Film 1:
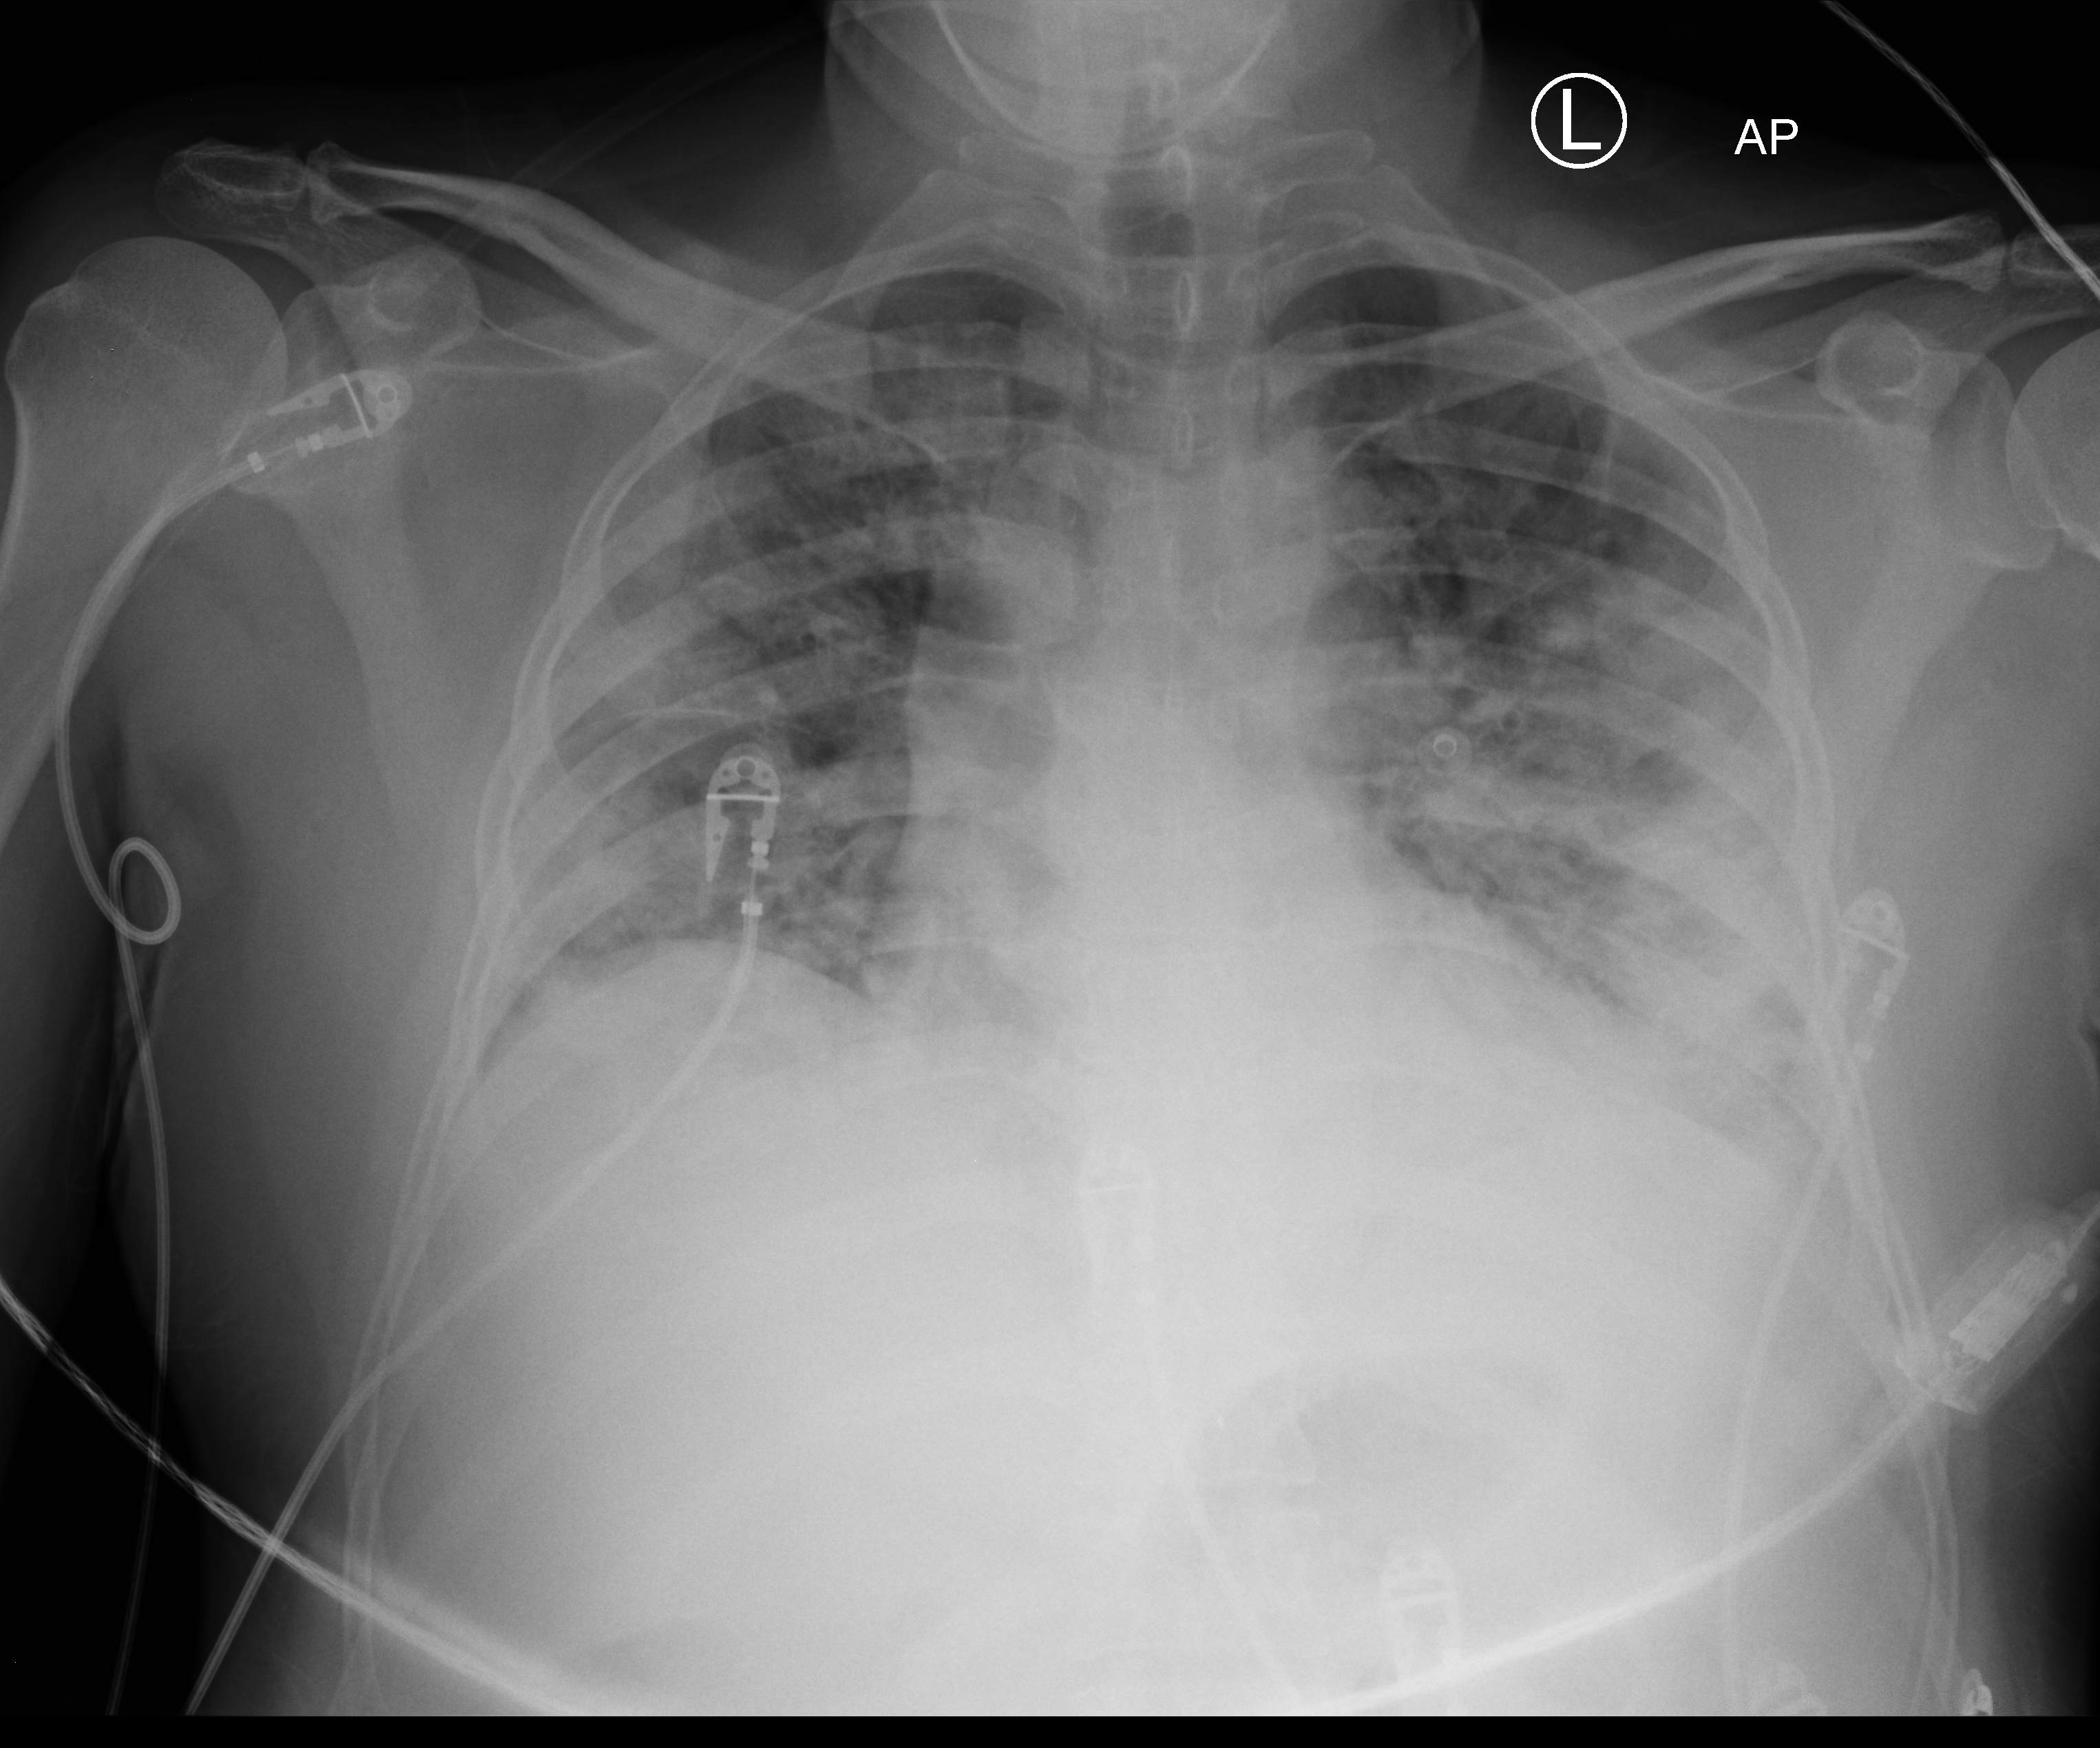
Chest X-ray, frontal view.
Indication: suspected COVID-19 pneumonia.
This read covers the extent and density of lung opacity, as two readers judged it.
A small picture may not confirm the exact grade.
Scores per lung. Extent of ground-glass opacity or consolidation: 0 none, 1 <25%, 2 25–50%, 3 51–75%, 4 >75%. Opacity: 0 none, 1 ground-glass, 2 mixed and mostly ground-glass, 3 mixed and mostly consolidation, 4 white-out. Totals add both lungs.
{"reads": [{"right_extent": 4, "right_opacity": 3, "left_extent": 4, "left_opacity": 3}, {"right_extent": 4, "right_opacity": 2, "left_extent": 3, "left_opacity": 3}]}
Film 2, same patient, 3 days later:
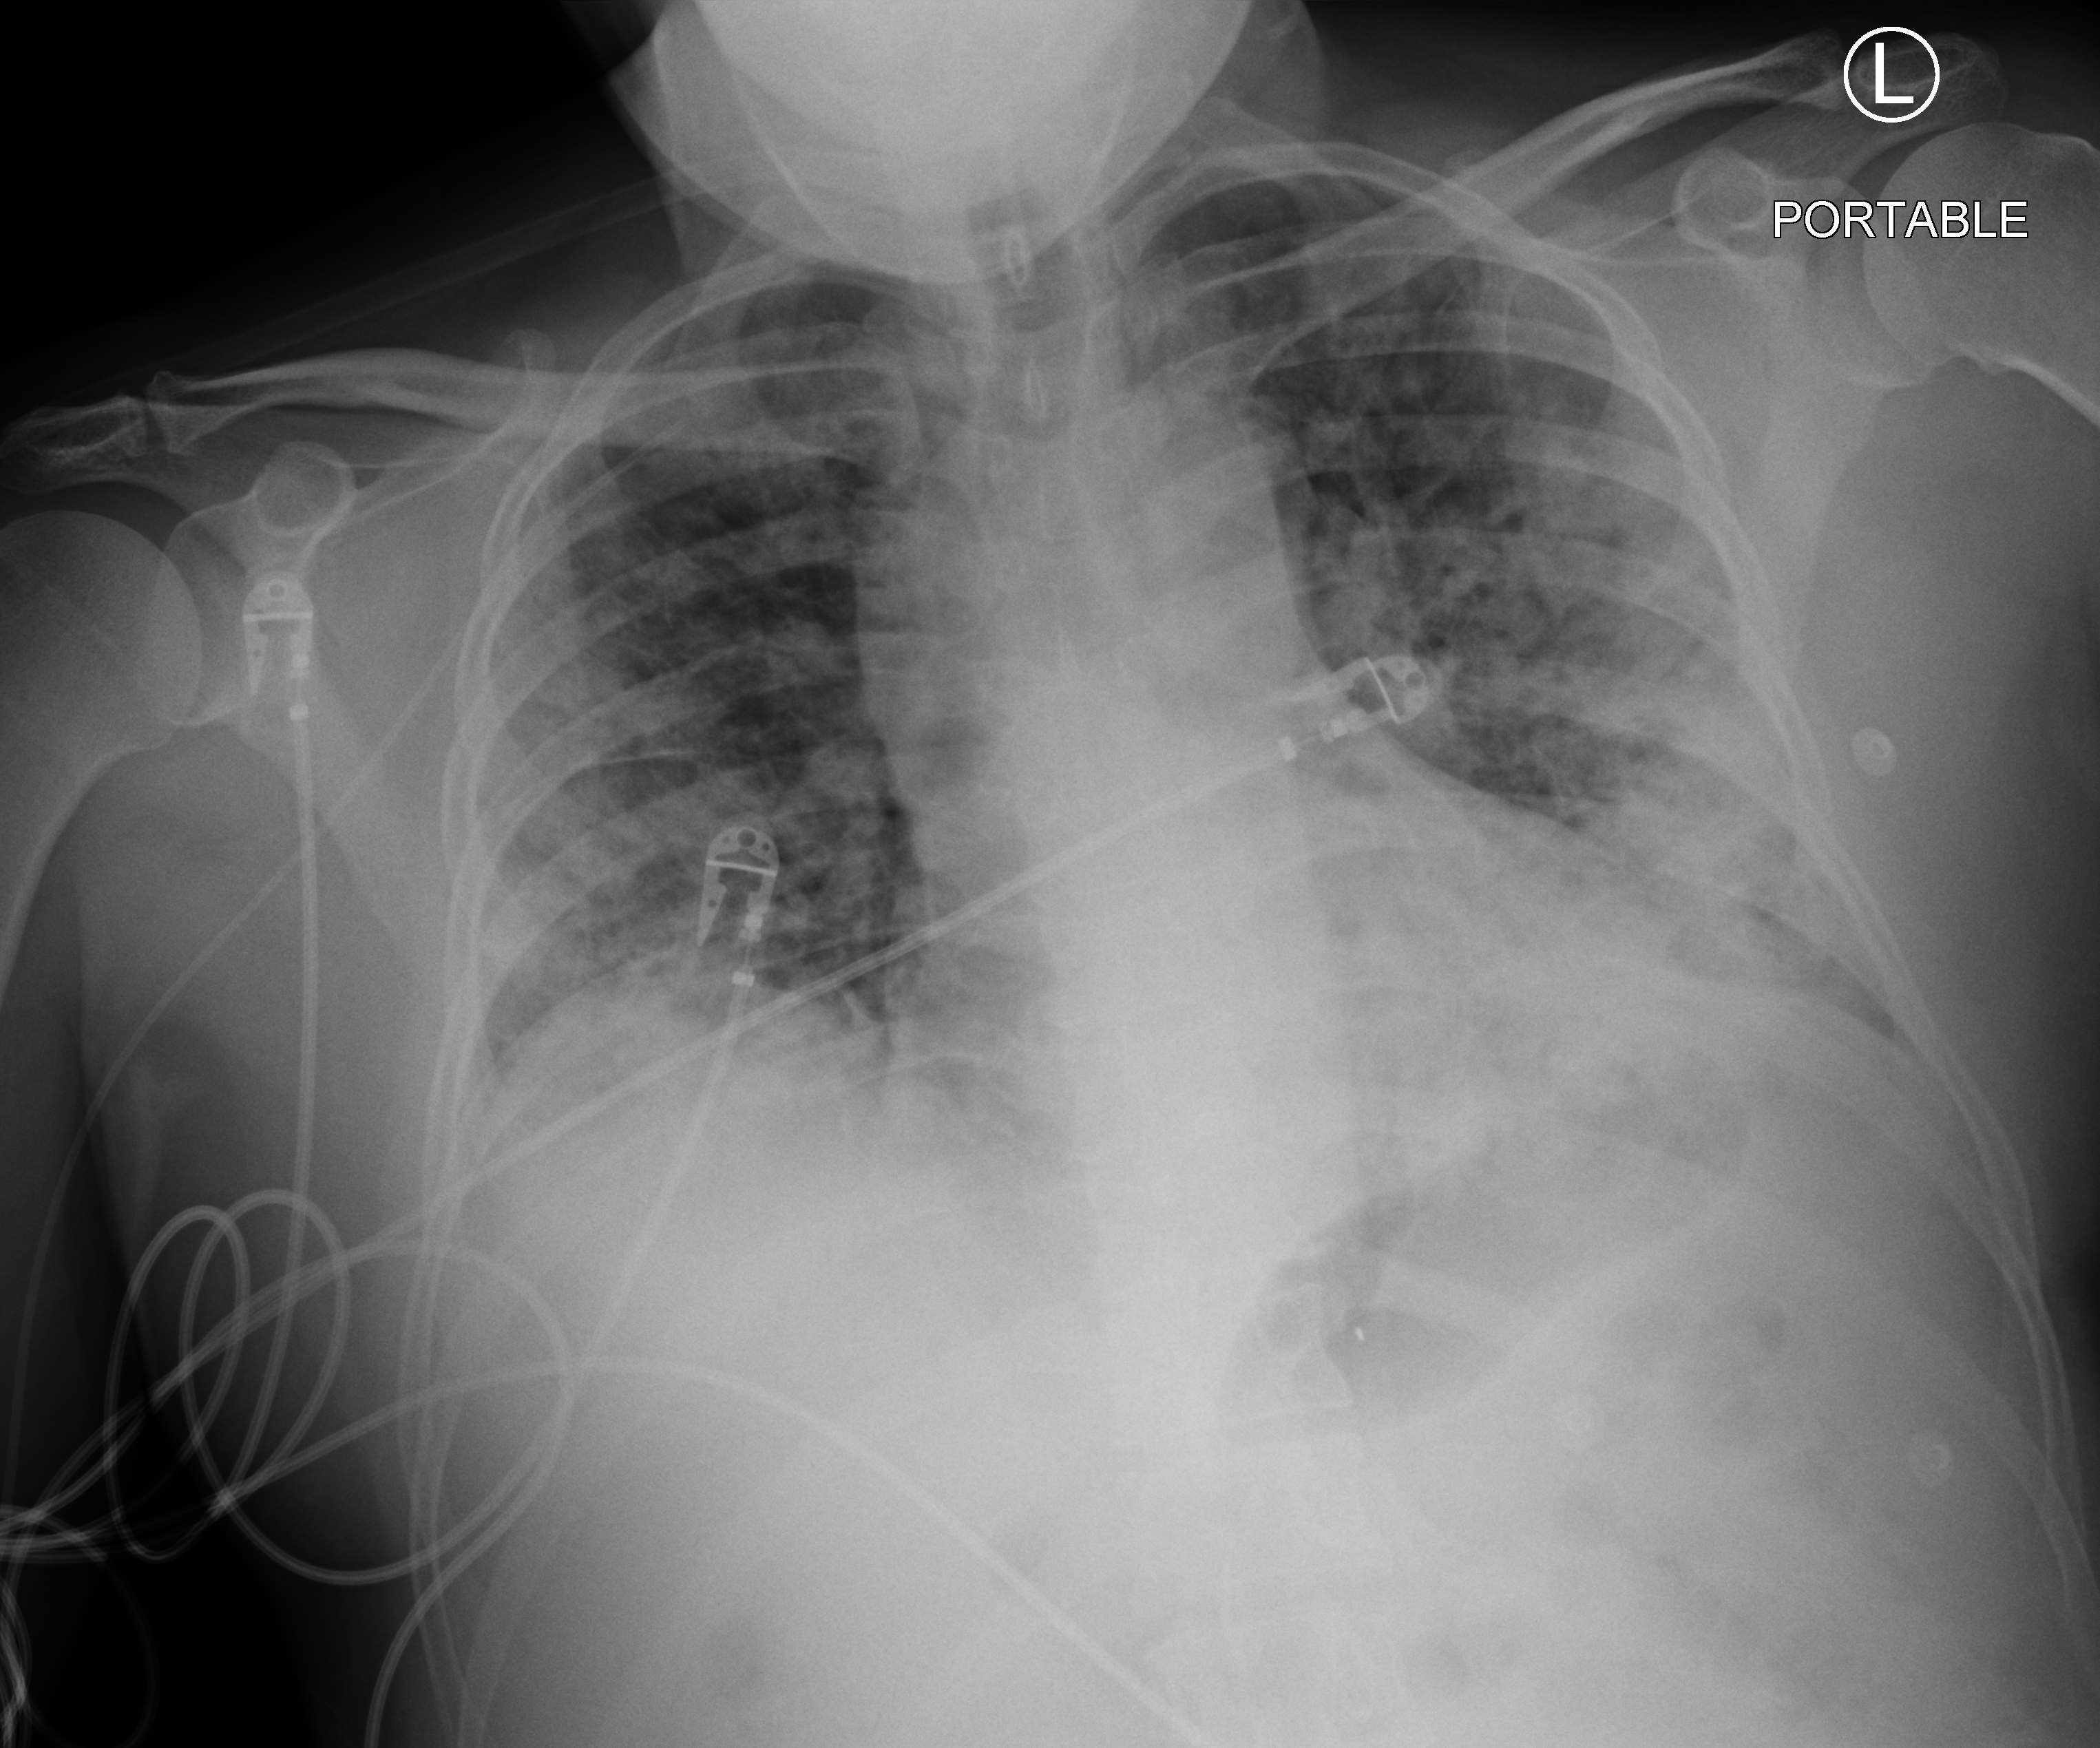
{"reads": [{"right_extent": 4, "right_opacity": 3, "left_extent": 4, "left_opacity": 3}, {"right_extent": 4, "right_opacity": 2, "left_extent": 4, "left_opacity": 2}]}
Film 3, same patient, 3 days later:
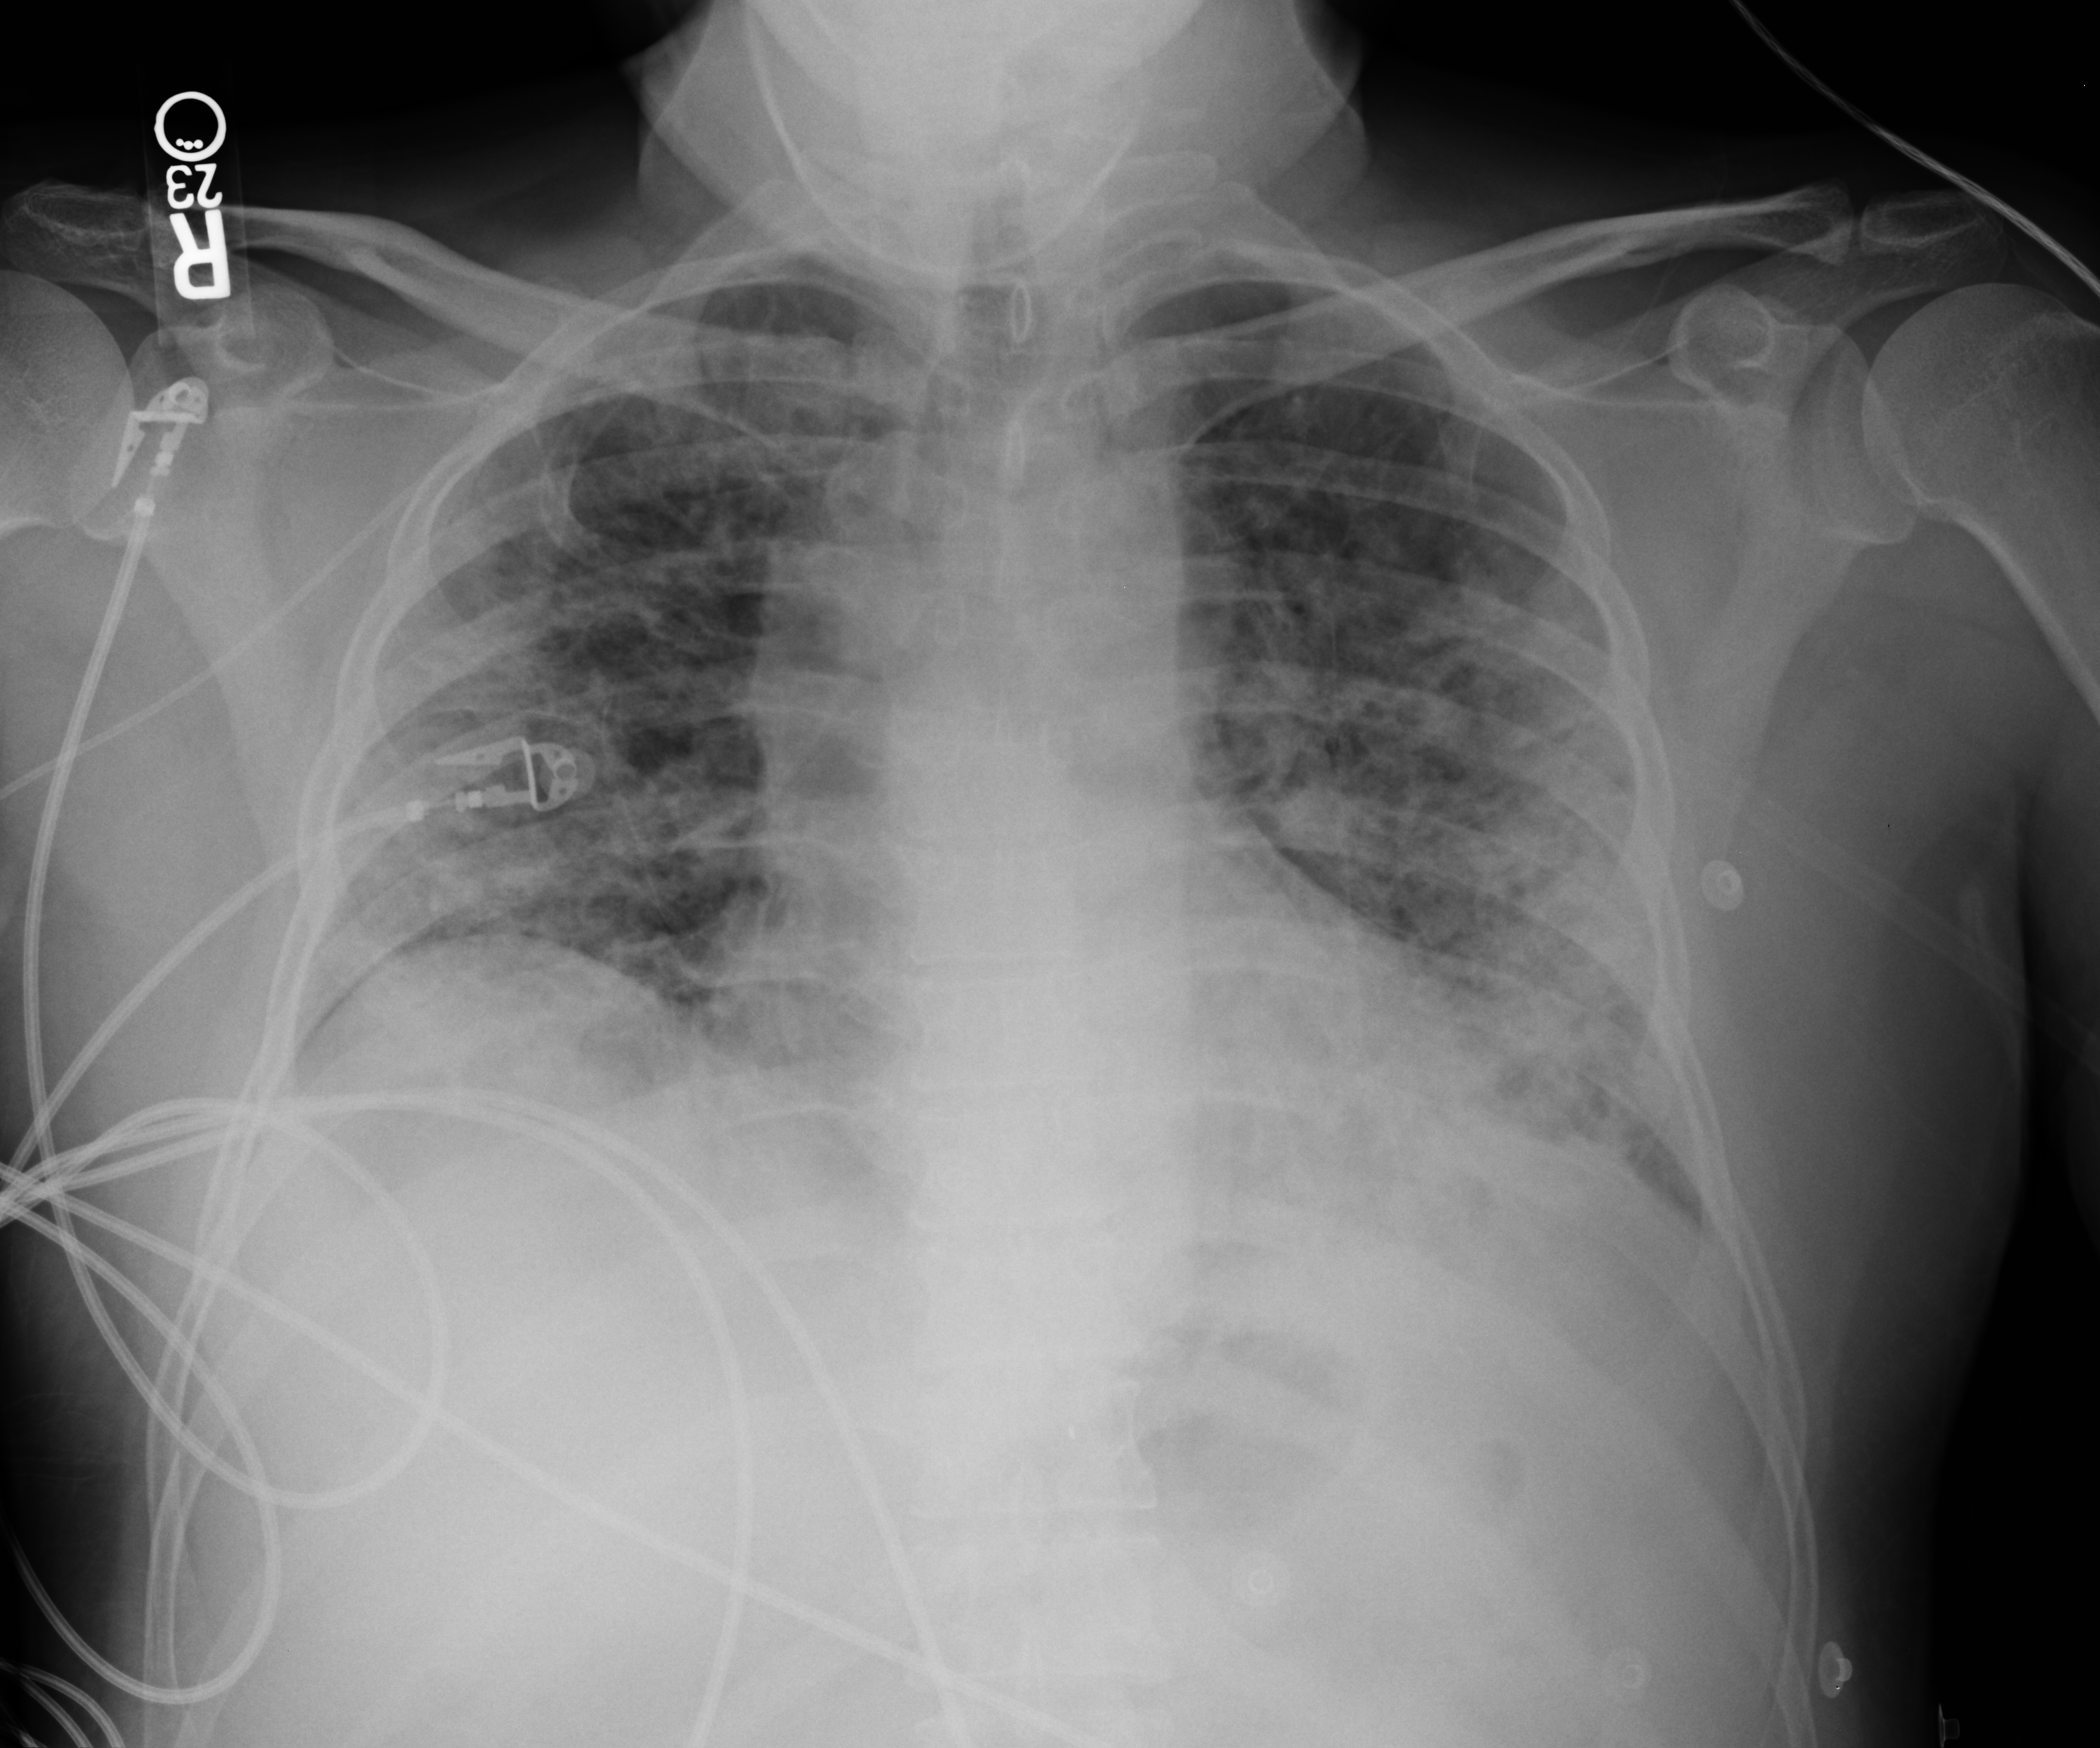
{"reads": [{"right_extent": 4, "right_opacity": 3, "left_extent": 4, "left_opacity": 3}, {"right_extent": 4, "right_opacity": 2, "left_extent": 4, "left_opacity": 2}]}
From the first film to the last, mean total extent rose from 7.5 to 8 of 8.